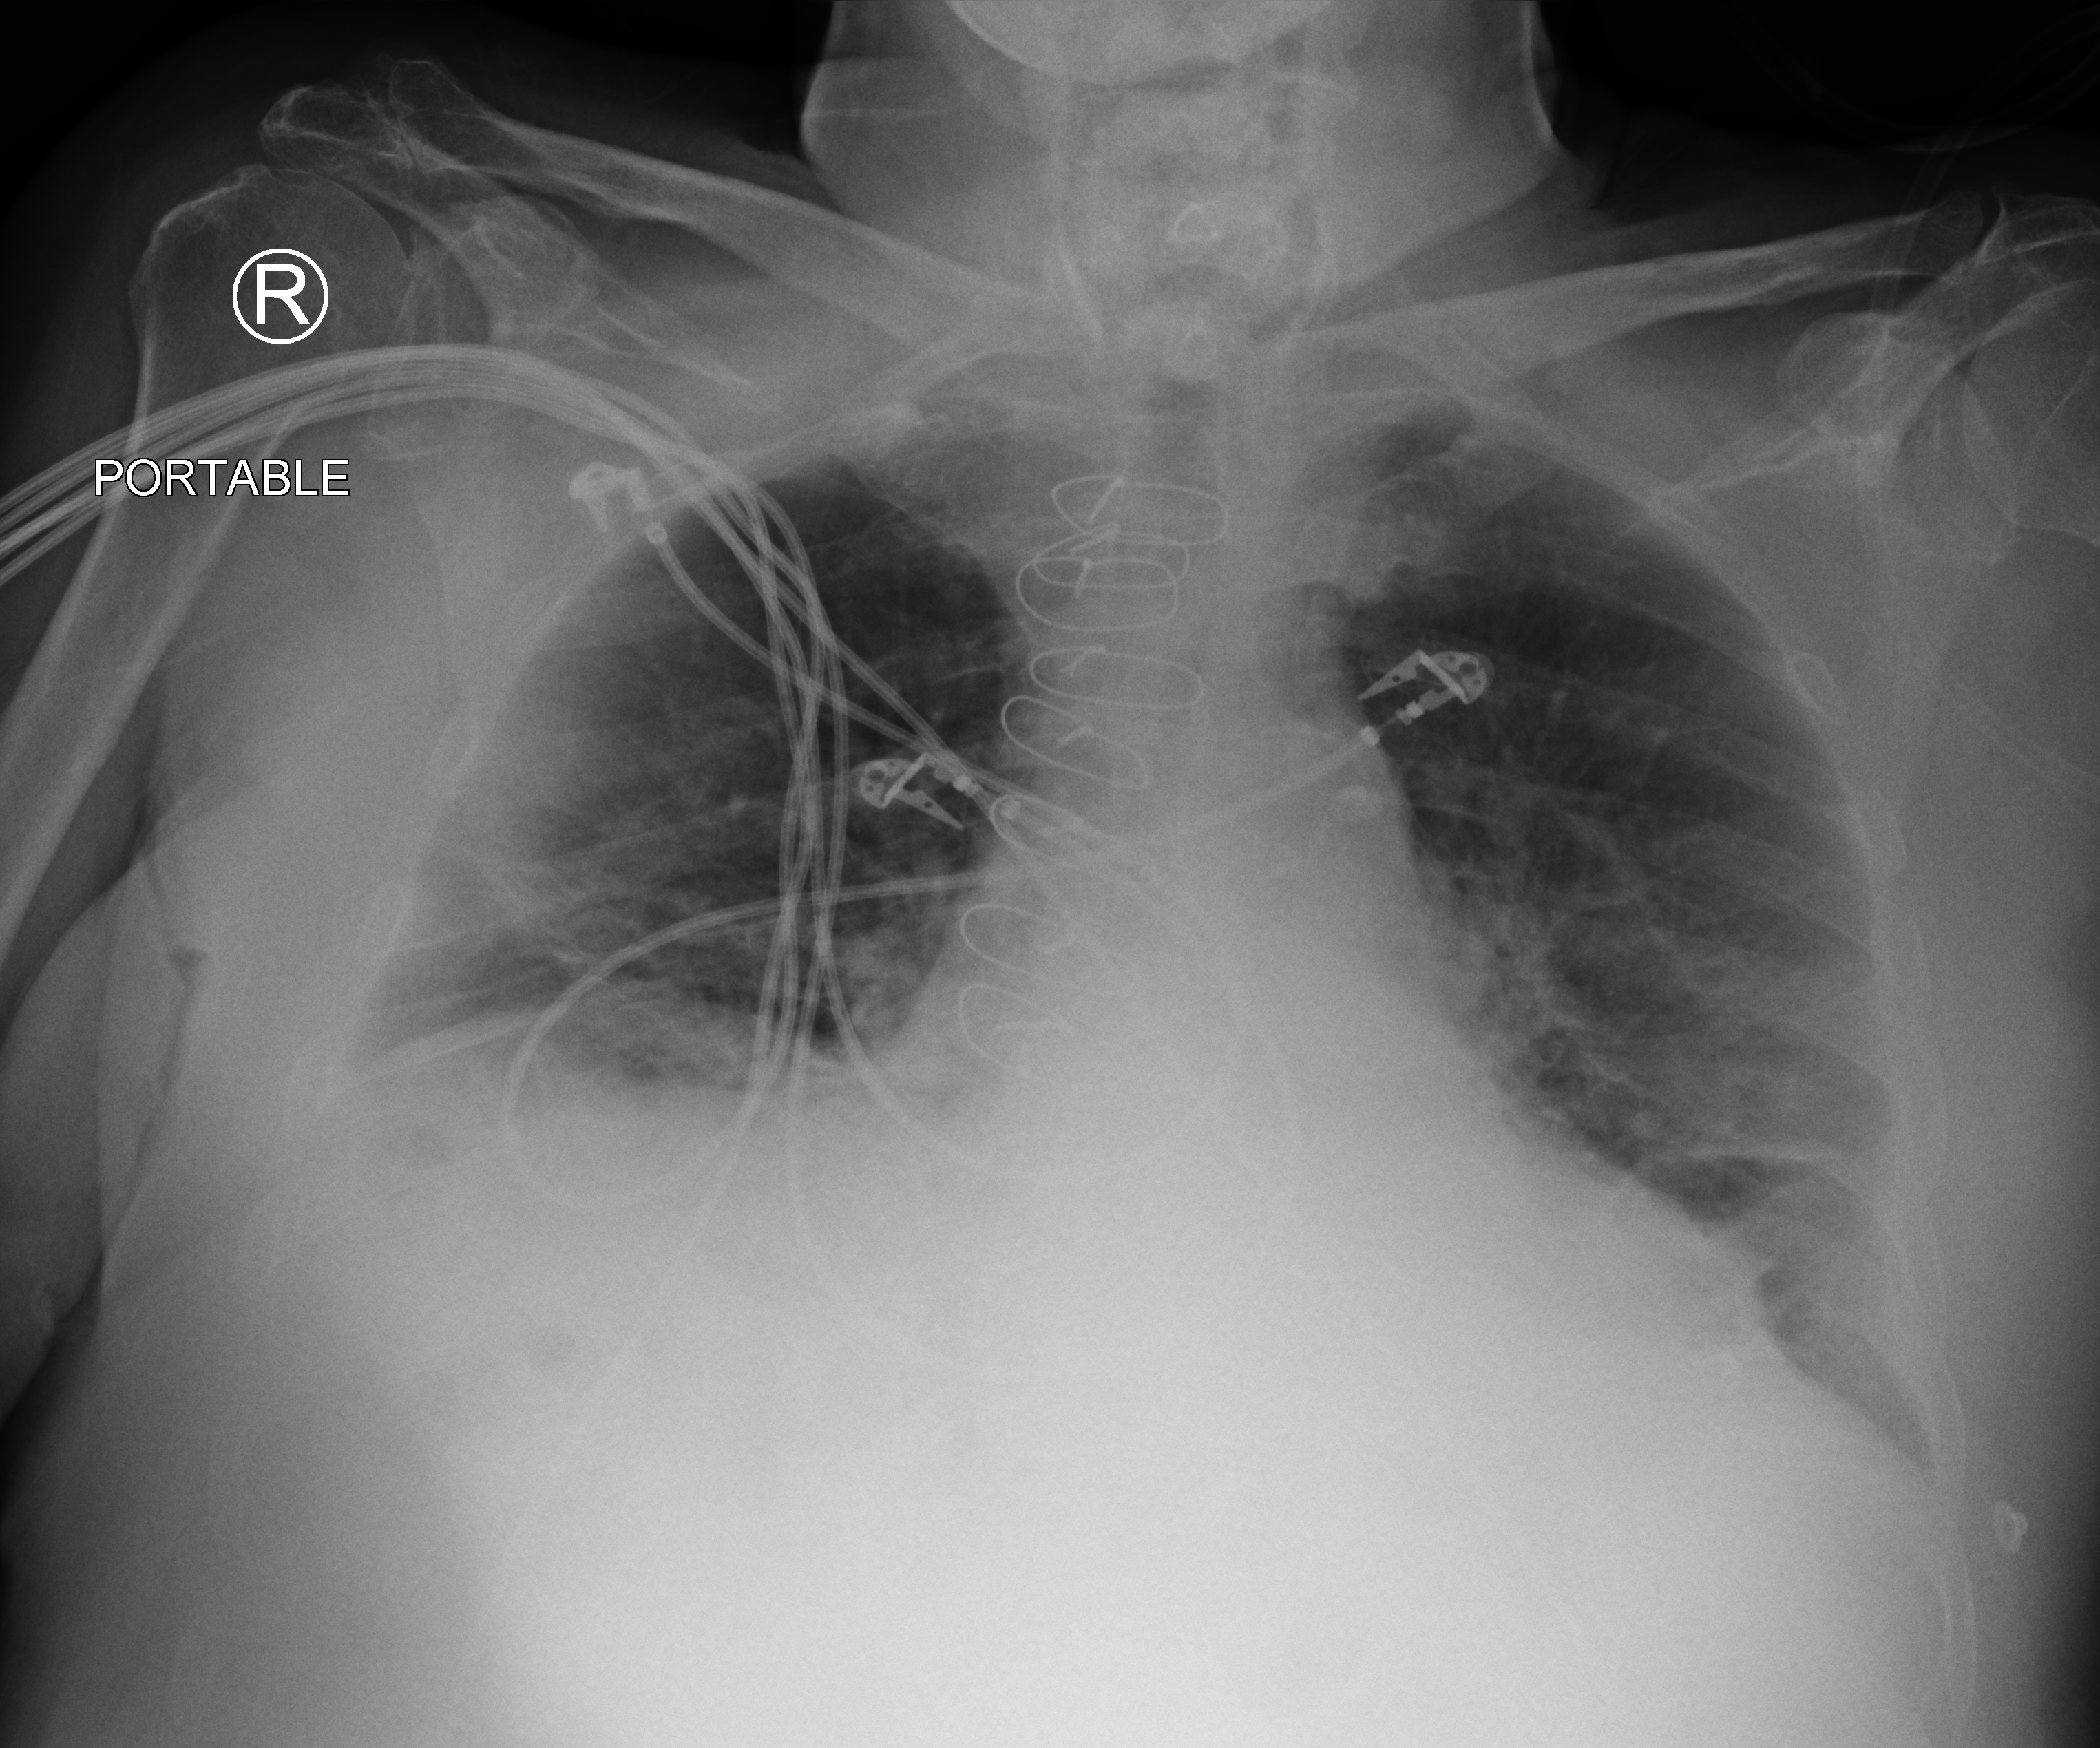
Chest X-ray, frontal view.
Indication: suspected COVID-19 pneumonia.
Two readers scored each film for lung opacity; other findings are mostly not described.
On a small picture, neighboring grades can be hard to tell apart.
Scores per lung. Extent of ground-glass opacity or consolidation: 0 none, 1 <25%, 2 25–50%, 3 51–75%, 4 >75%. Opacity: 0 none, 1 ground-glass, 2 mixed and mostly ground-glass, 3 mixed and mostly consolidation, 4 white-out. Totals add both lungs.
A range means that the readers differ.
Right lung extent 1, opacity 1; left lung extent 1–2, opacity 1. Mean totals: extent 2.5 of 8, opacity 2 of 8.